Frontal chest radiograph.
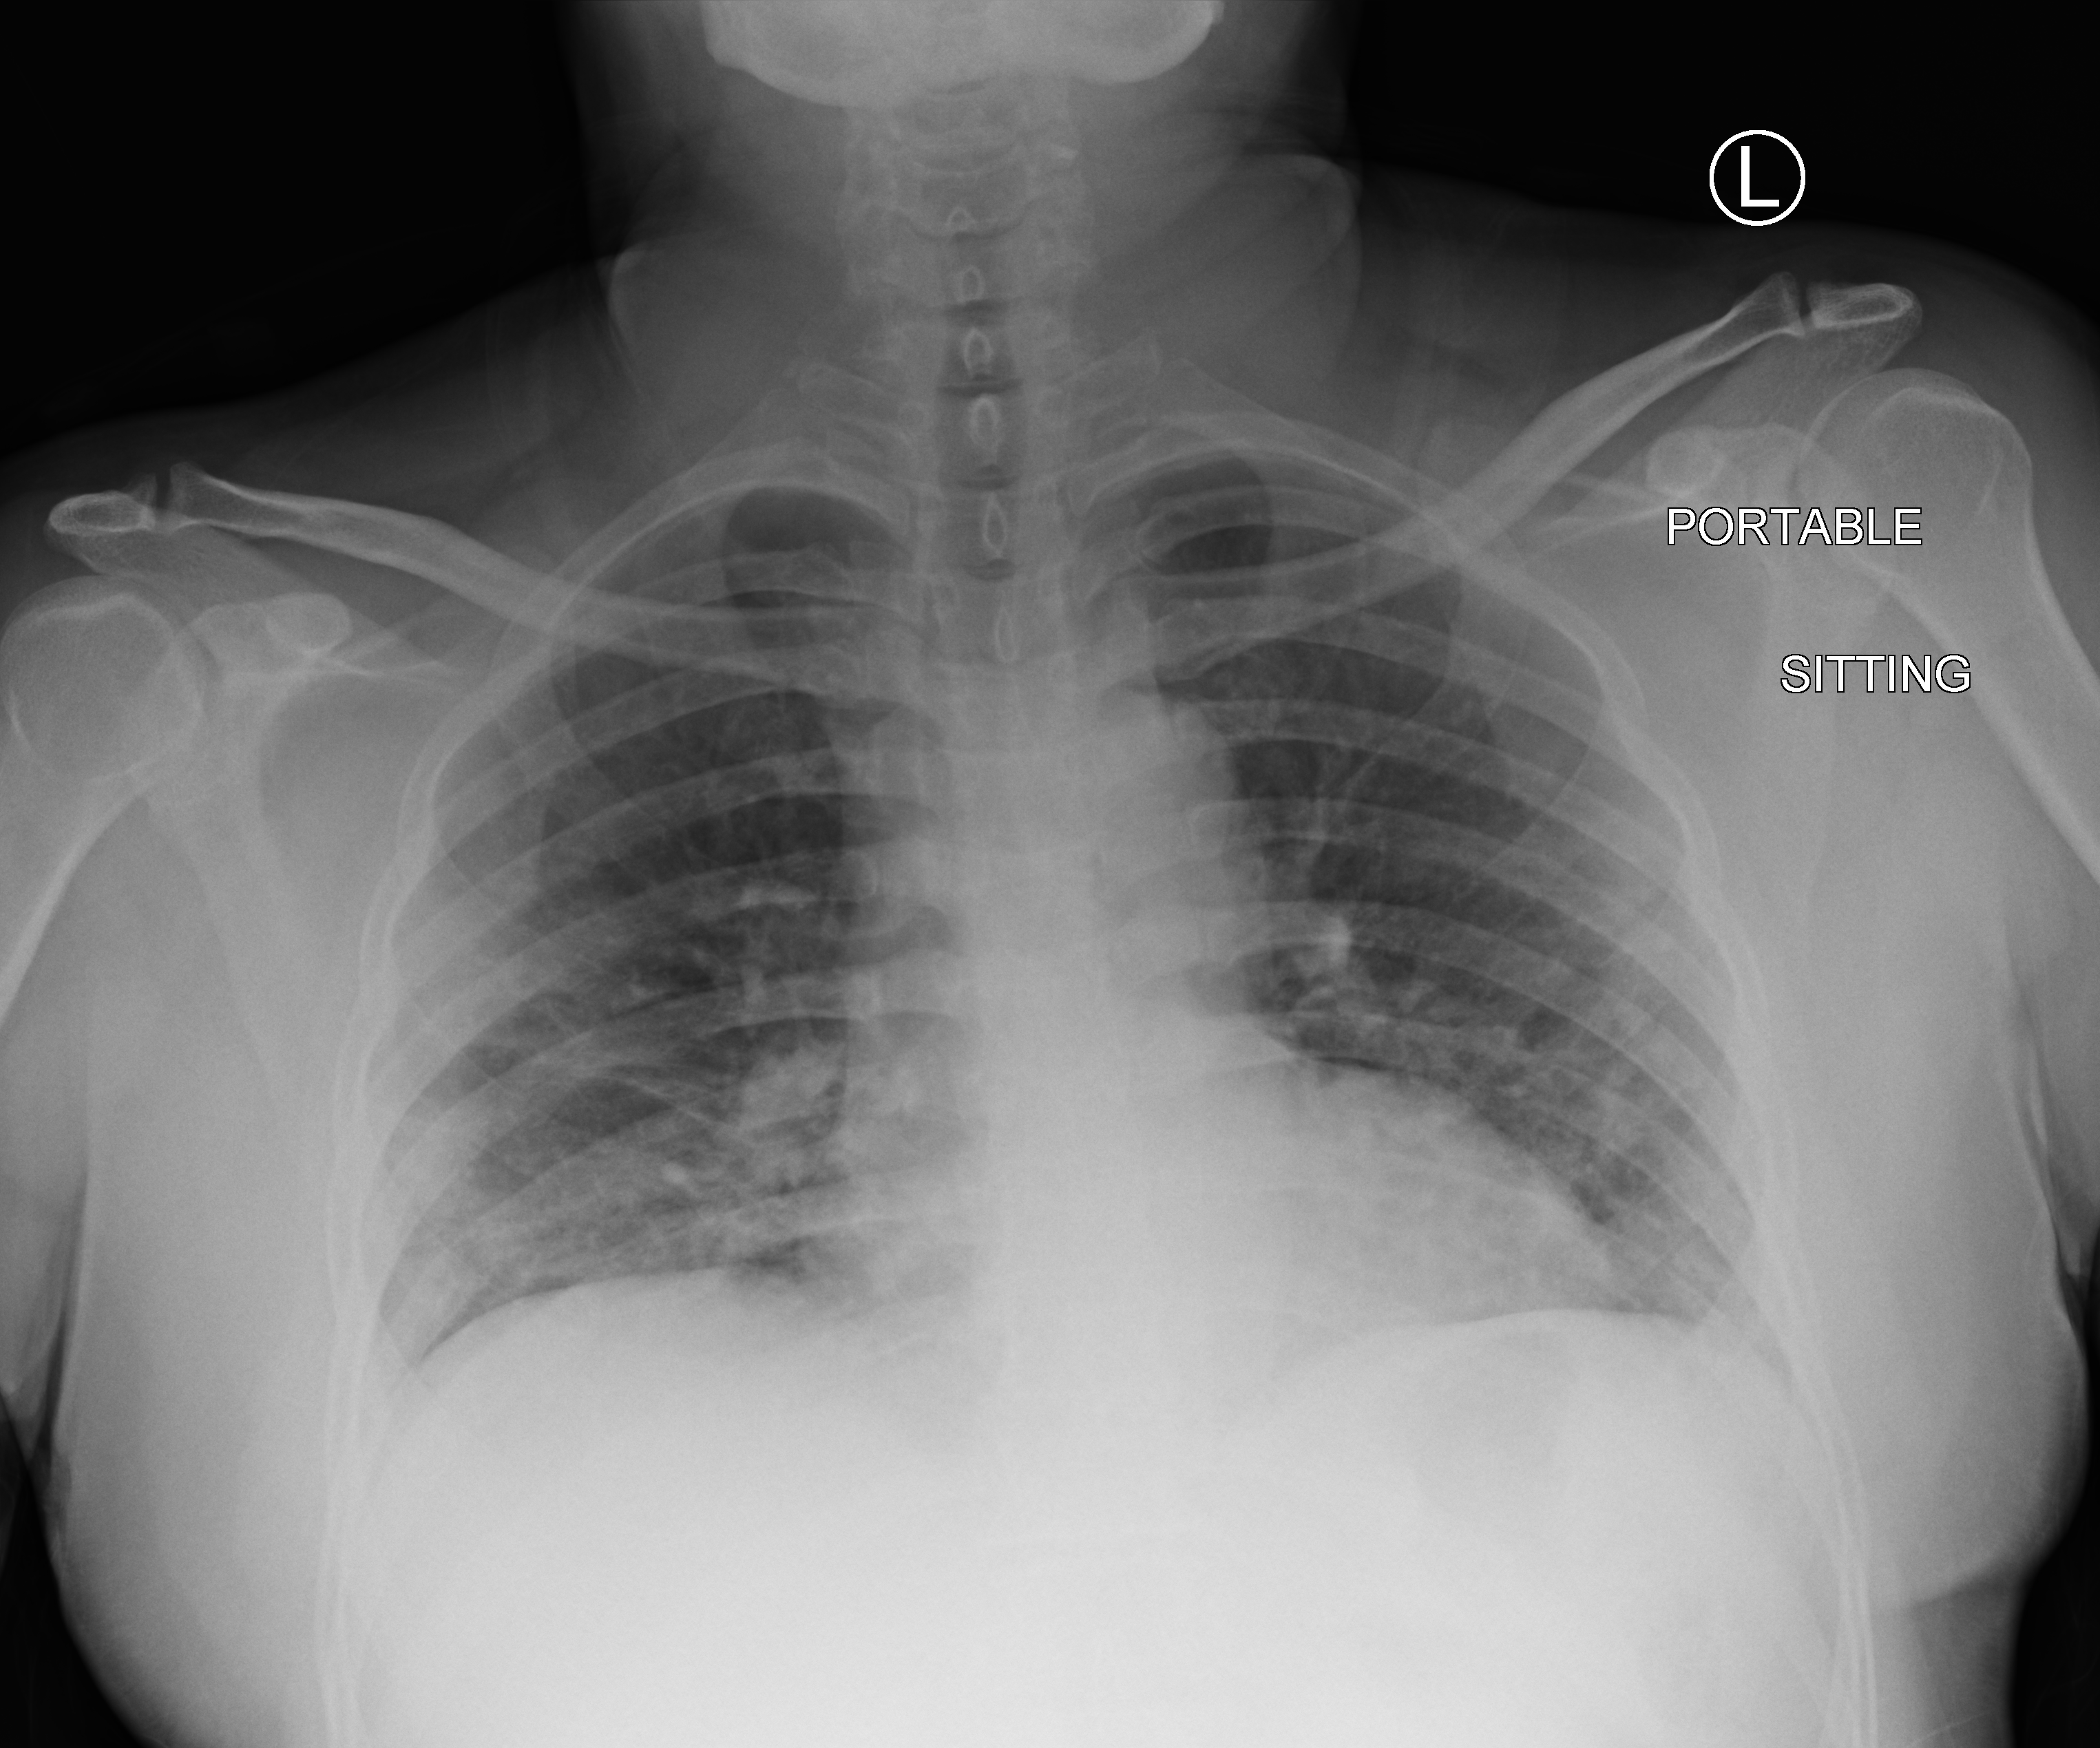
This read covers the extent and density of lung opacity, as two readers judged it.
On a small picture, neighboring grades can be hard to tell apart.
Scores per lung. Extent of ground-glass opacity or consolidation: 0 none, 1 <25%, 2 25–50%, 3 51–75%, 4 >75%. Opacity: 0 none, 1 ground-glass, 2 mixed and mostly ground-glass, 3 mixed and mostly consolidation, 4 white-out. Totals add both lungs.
Reader 1: extent right 2, left 2 (total 4); opacity right 2, left 2 (total 4).
Reader 2: extent right 2, left 2 (total 4); opacity right 2, left 2 (total 4).